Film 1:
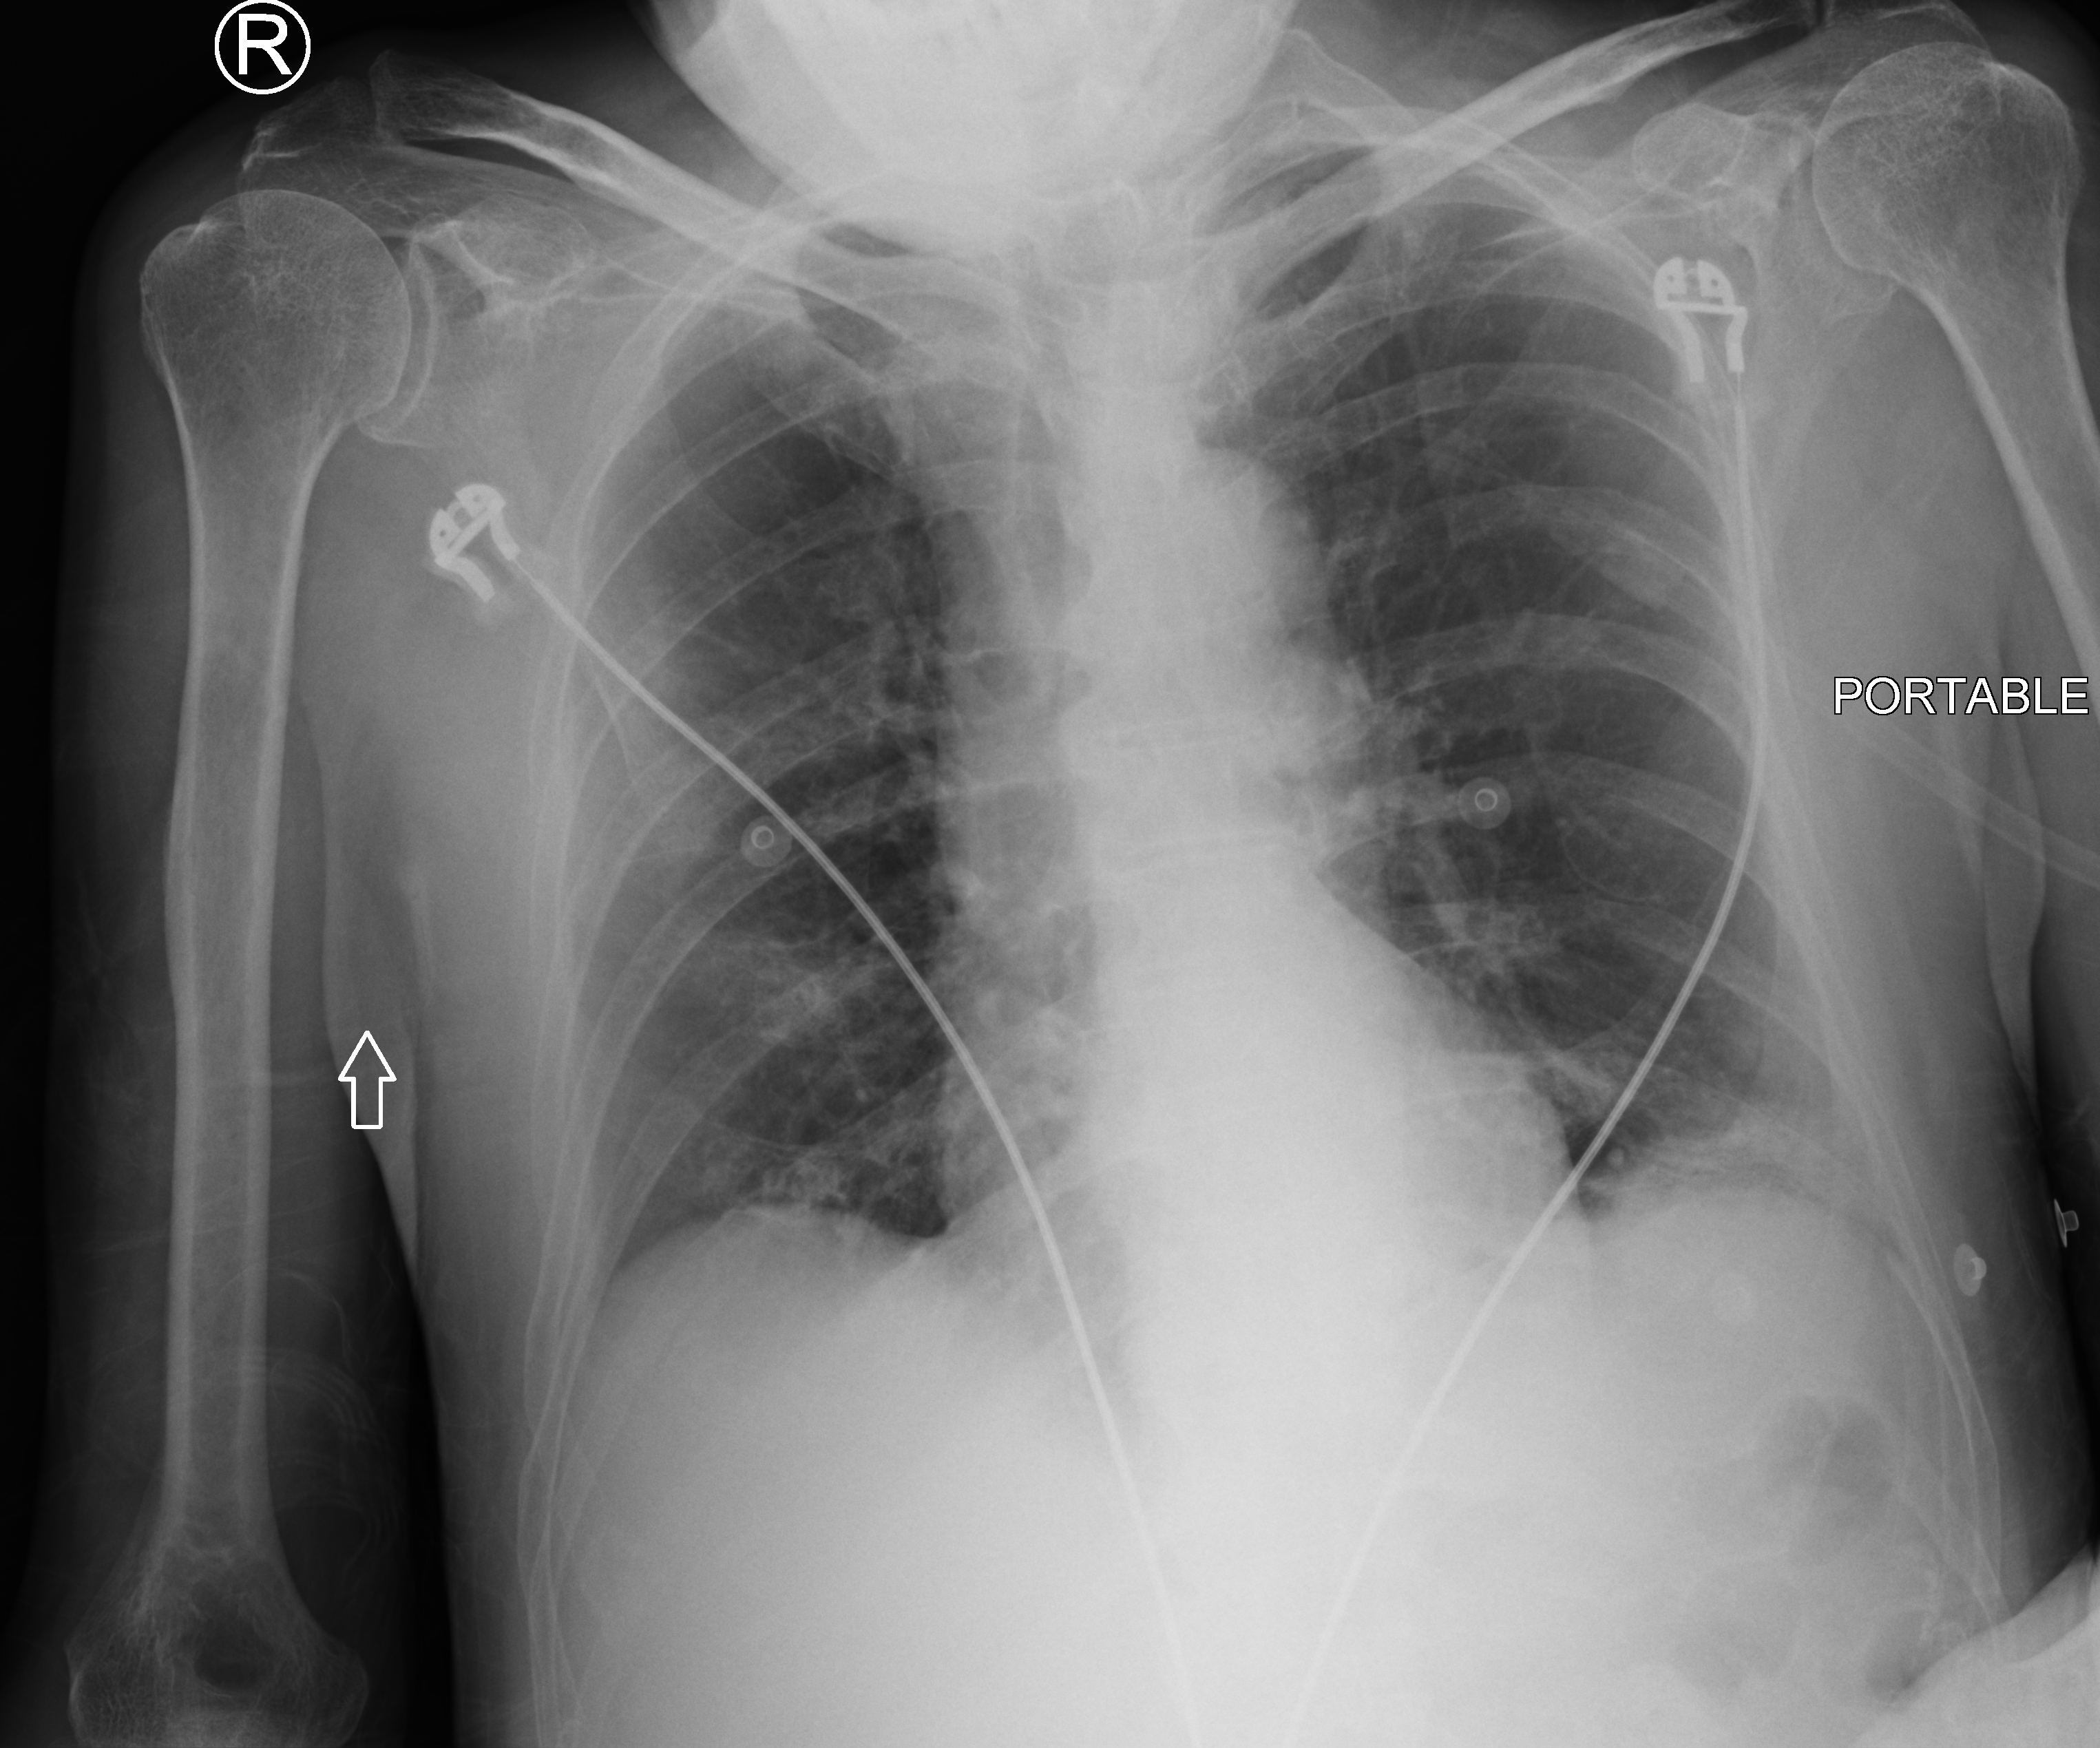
Frontal chest radiograph.
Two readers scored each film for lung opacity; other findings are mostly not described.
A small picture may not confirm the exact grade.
Right lung: one reader saw mixed opacity, mostly ground-glass, involving under 25%; the other saw mixed opacity, mostly ground-glass, involving 51–75%. Left lung: one reader saw mixed opacity, mostly consolidation, involving under 25%; the other saw mixed opacity, mostly ground-glass, involving under 25%.
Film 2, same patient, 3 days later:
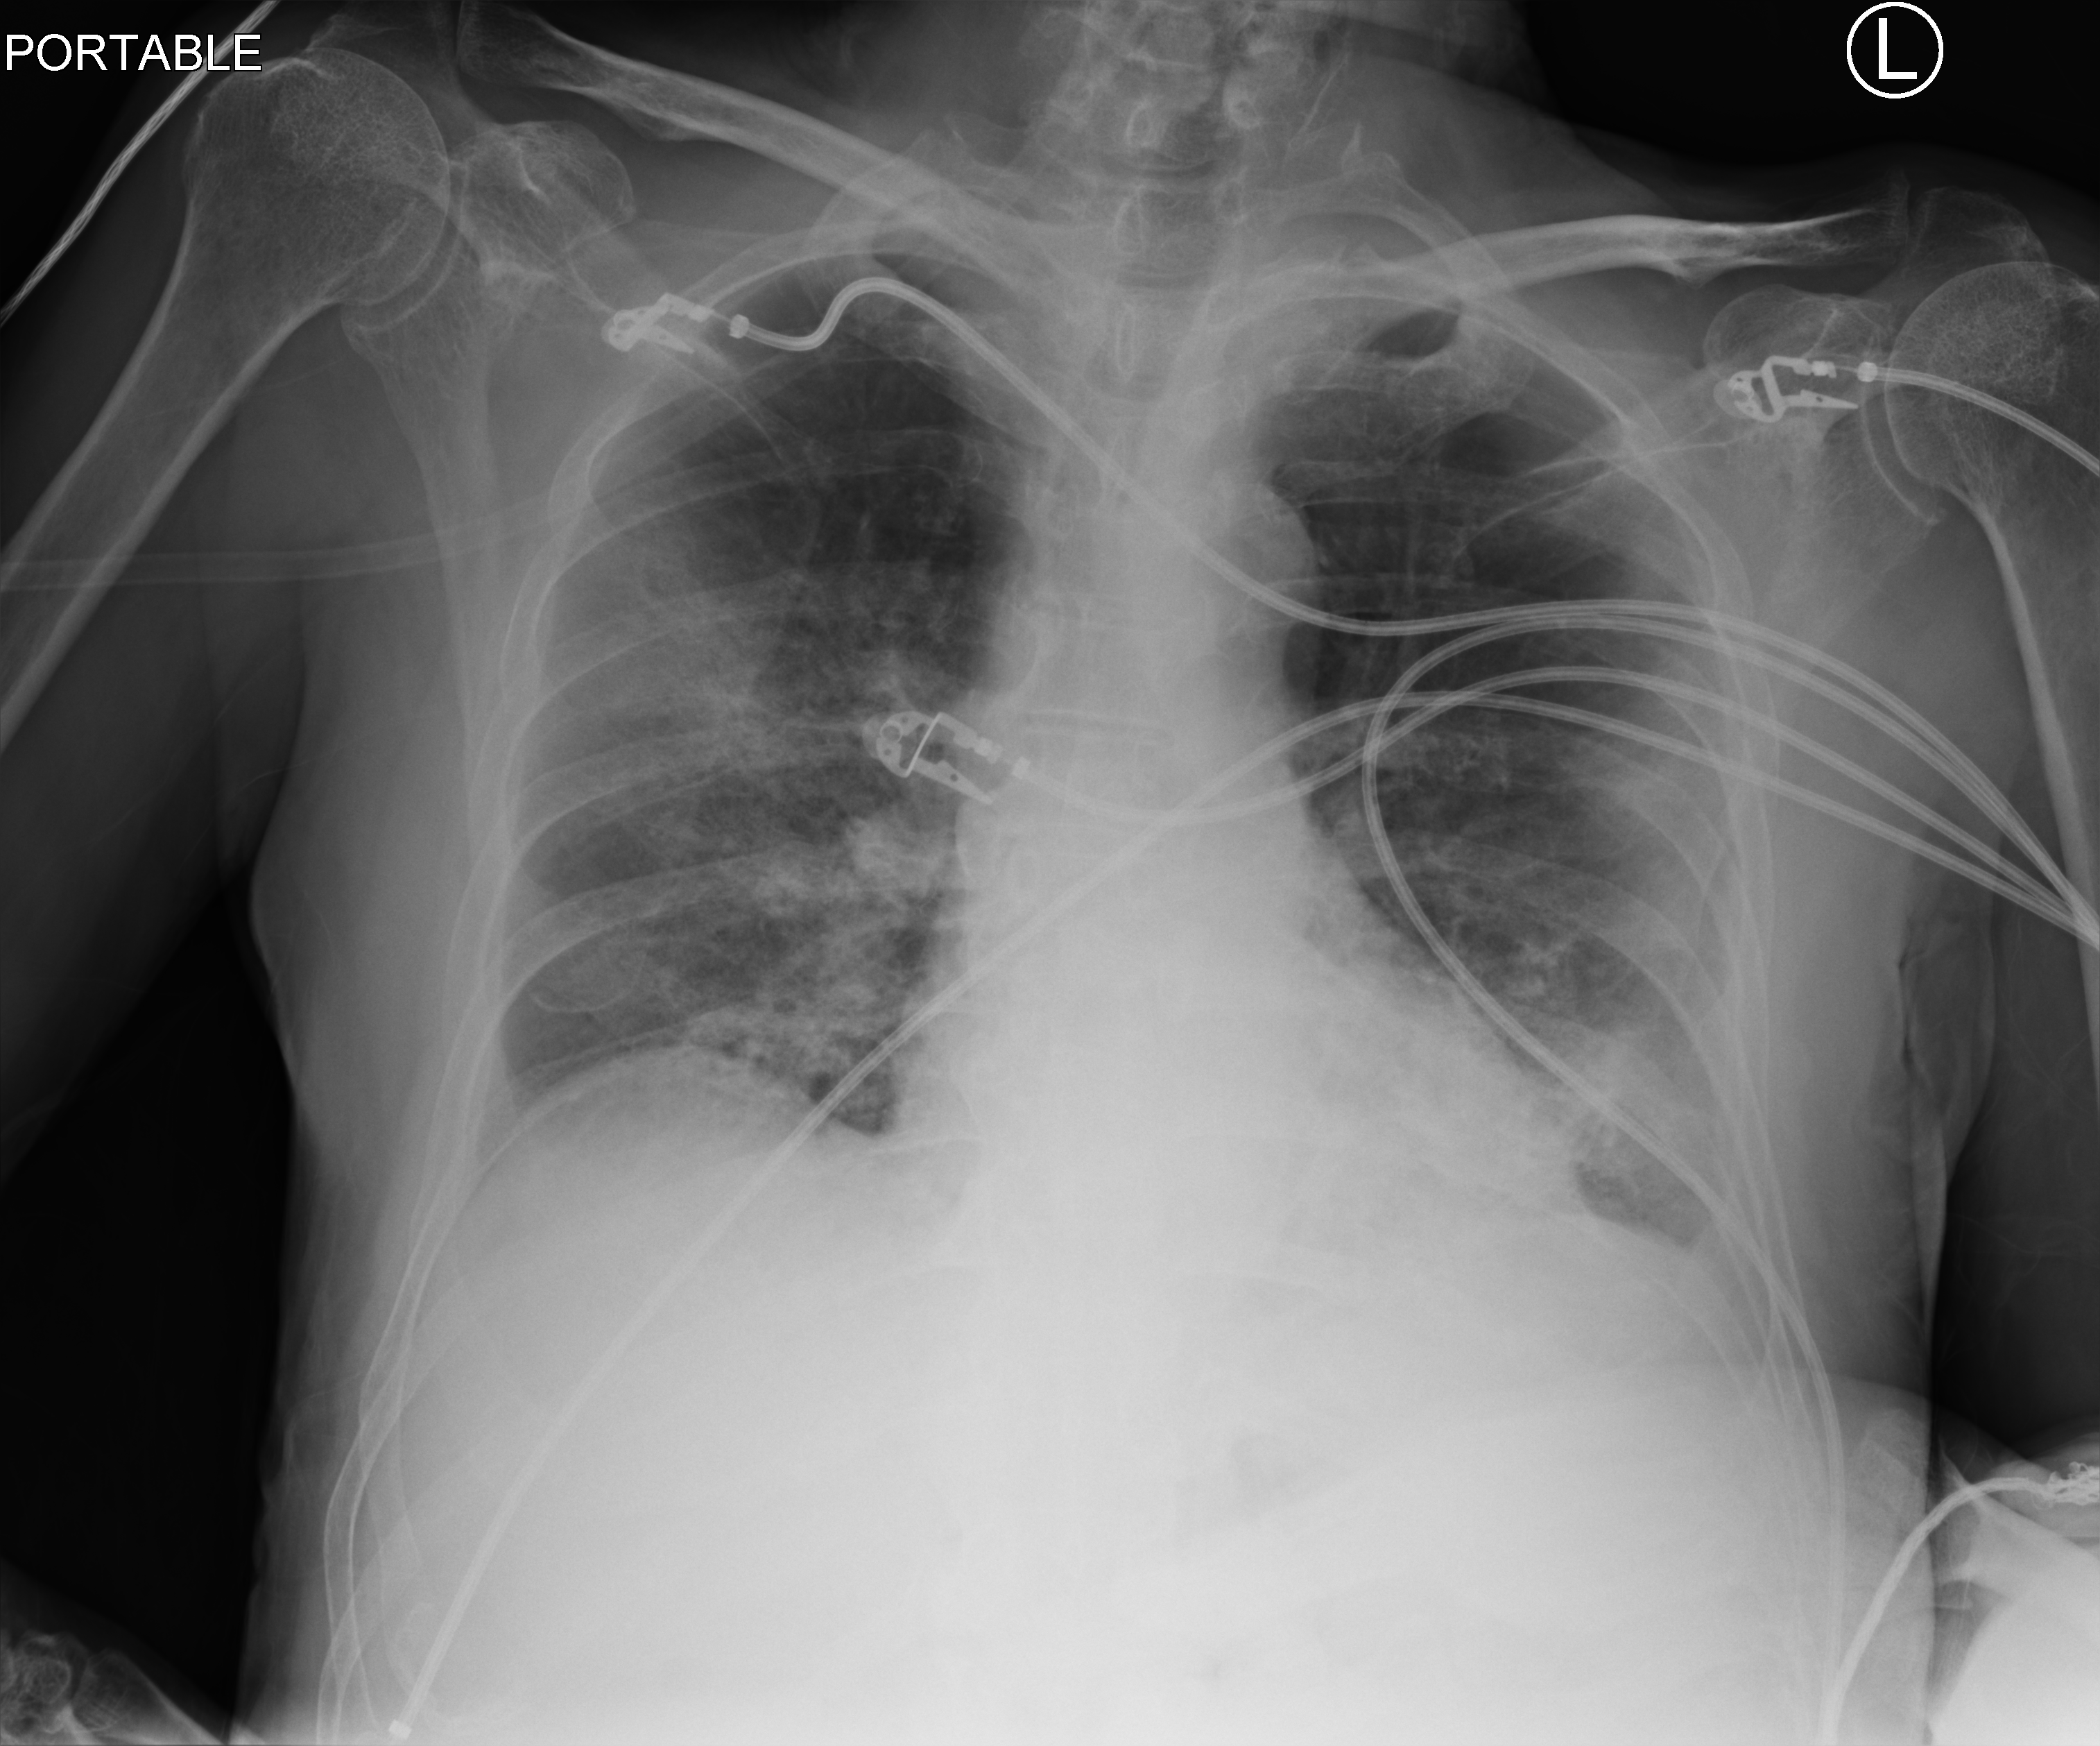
Right lung: one reader saw mixed opacity, mostly consolidation, involving 51–75%; the other saw mixed opacity, mostly ground-glass, involving 51–75%. Left lung: one reader saw mixed opacity, mostly consolidation, involving 51–75%; the other saw mixed opacity, mostly ground-glass, involving 51–75%.
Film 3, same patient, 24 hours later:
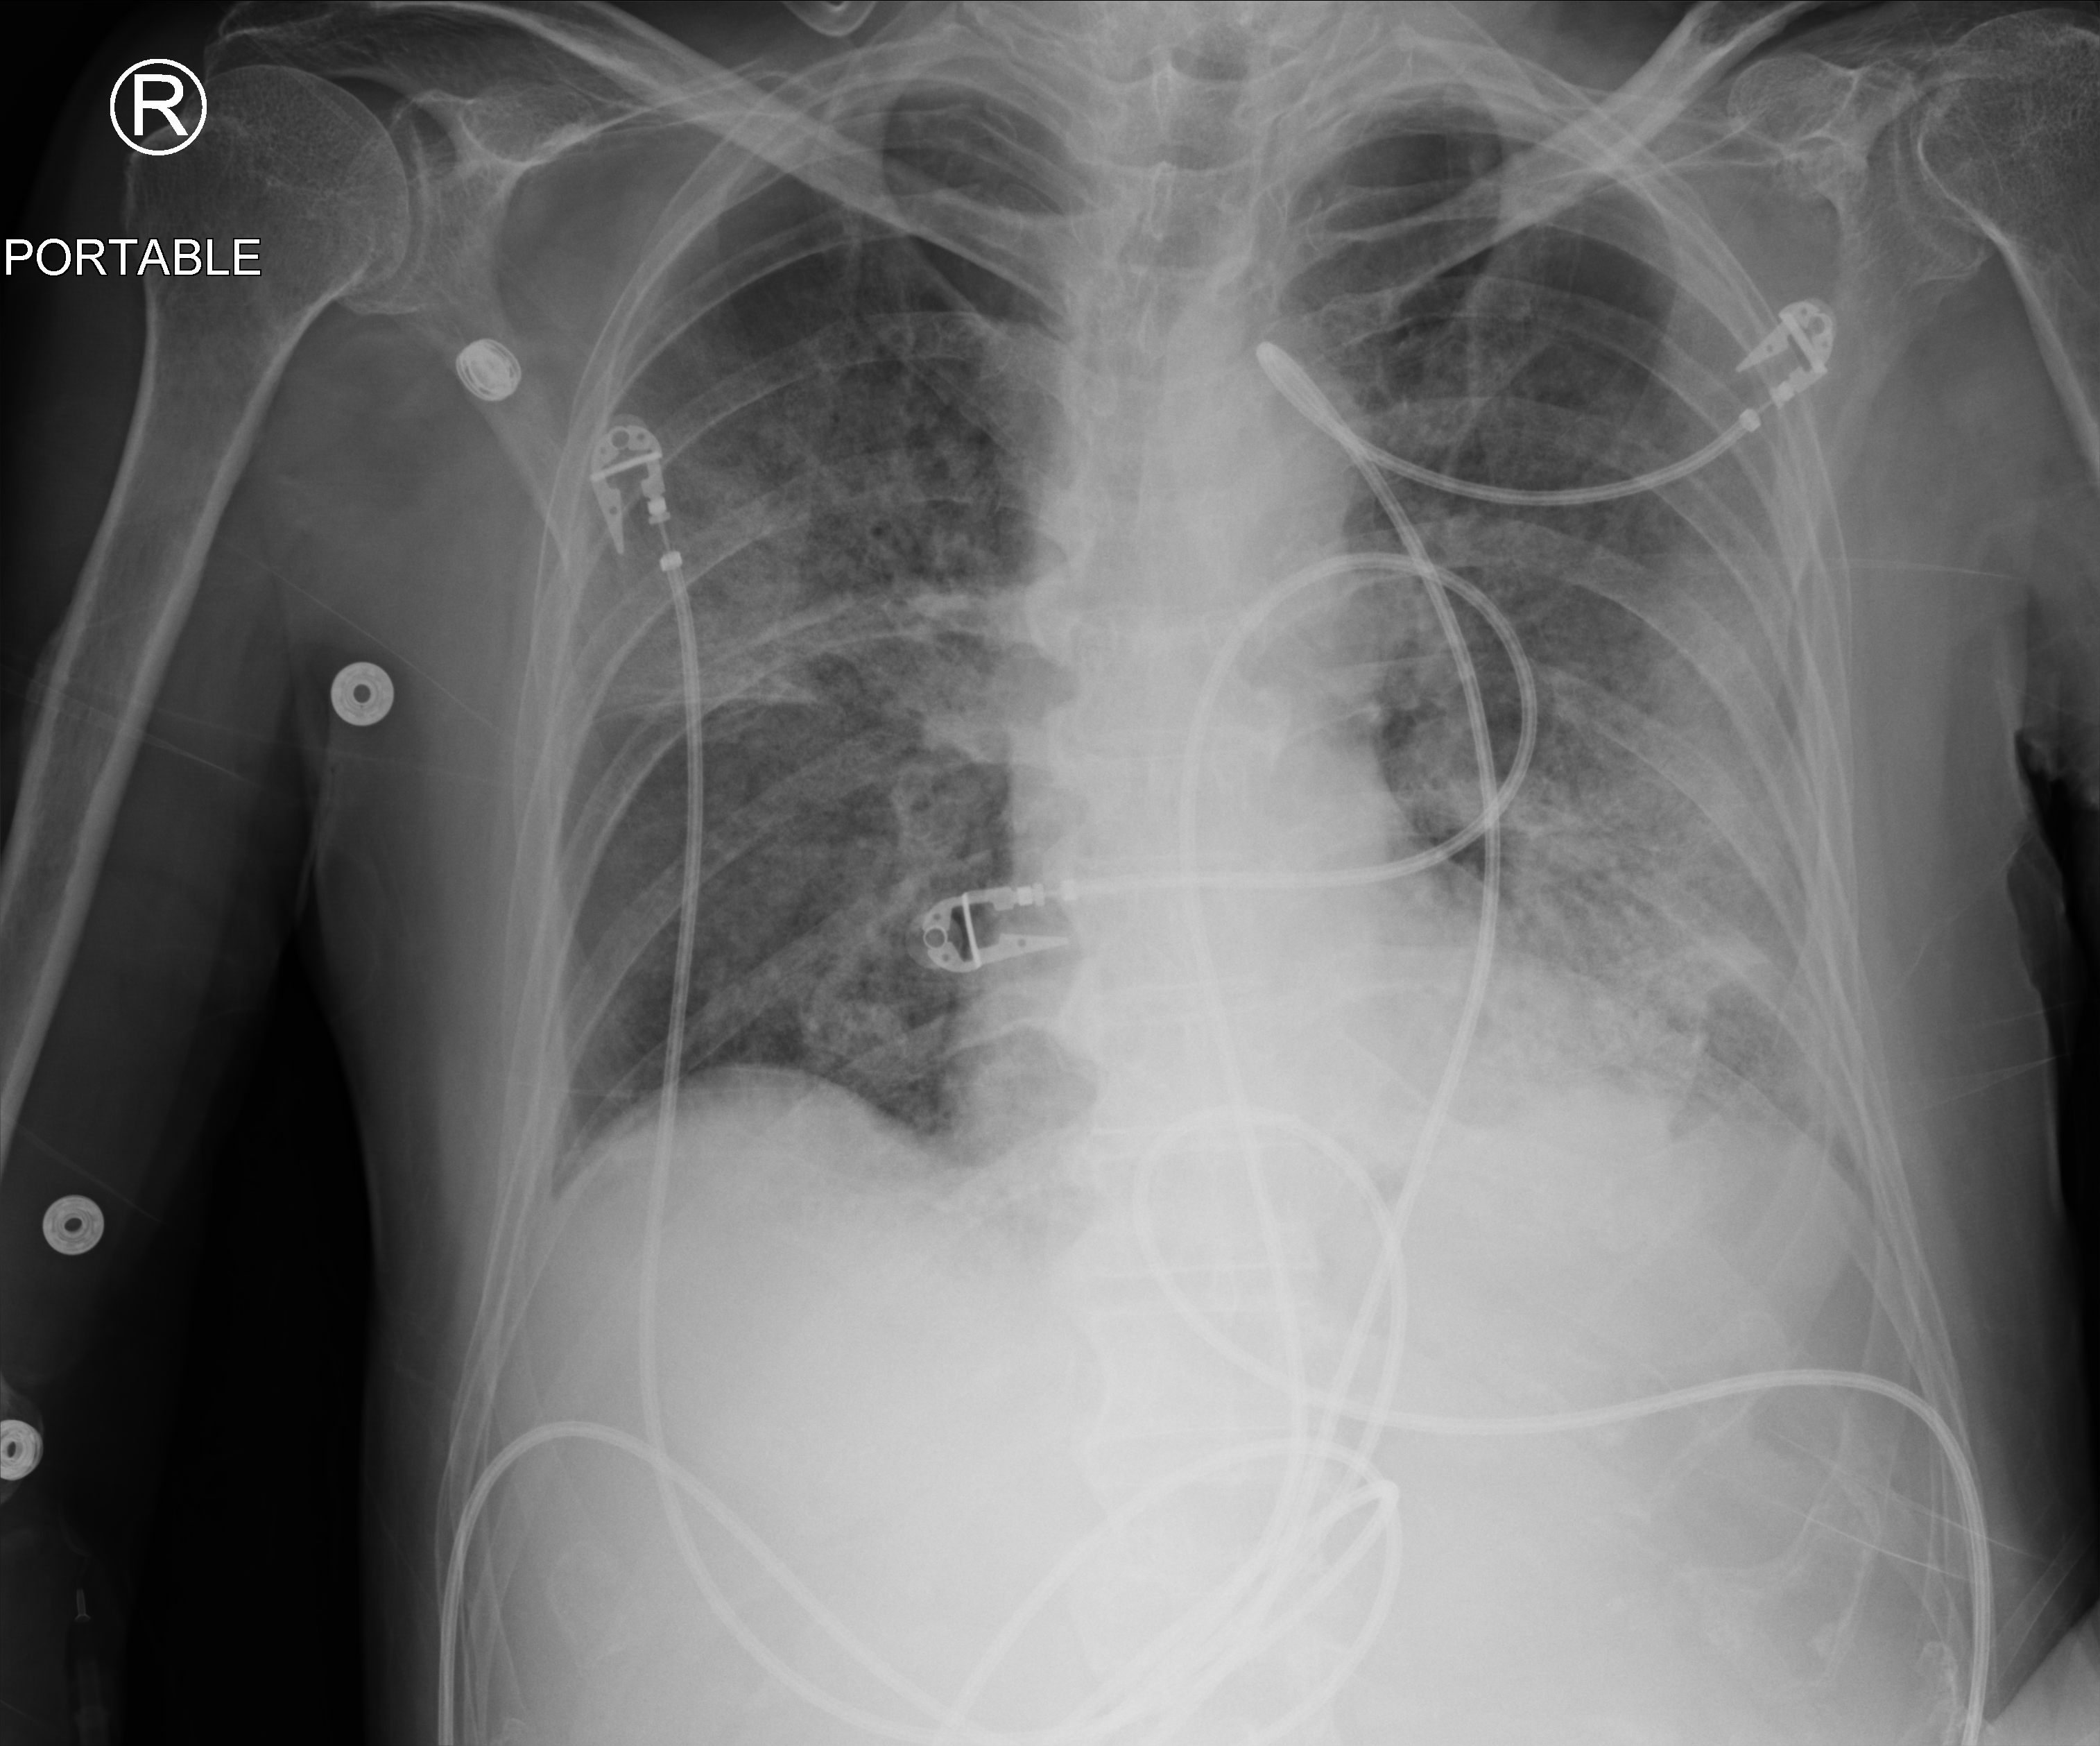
Right lung: one reader saw mixed opacity, mostly consolidation, involving 51–75%; the other saw mixed opacity, mostly ground-glass, involving 51–75%. Left lung: one reader saw mixed opacity, mostly consolidation, involving 51–75%; the other saw mixed opacity, mostly ground-glass, involving 51–75%.
From the first film to the last, mean total extent rose from 3 to 6 of 8.